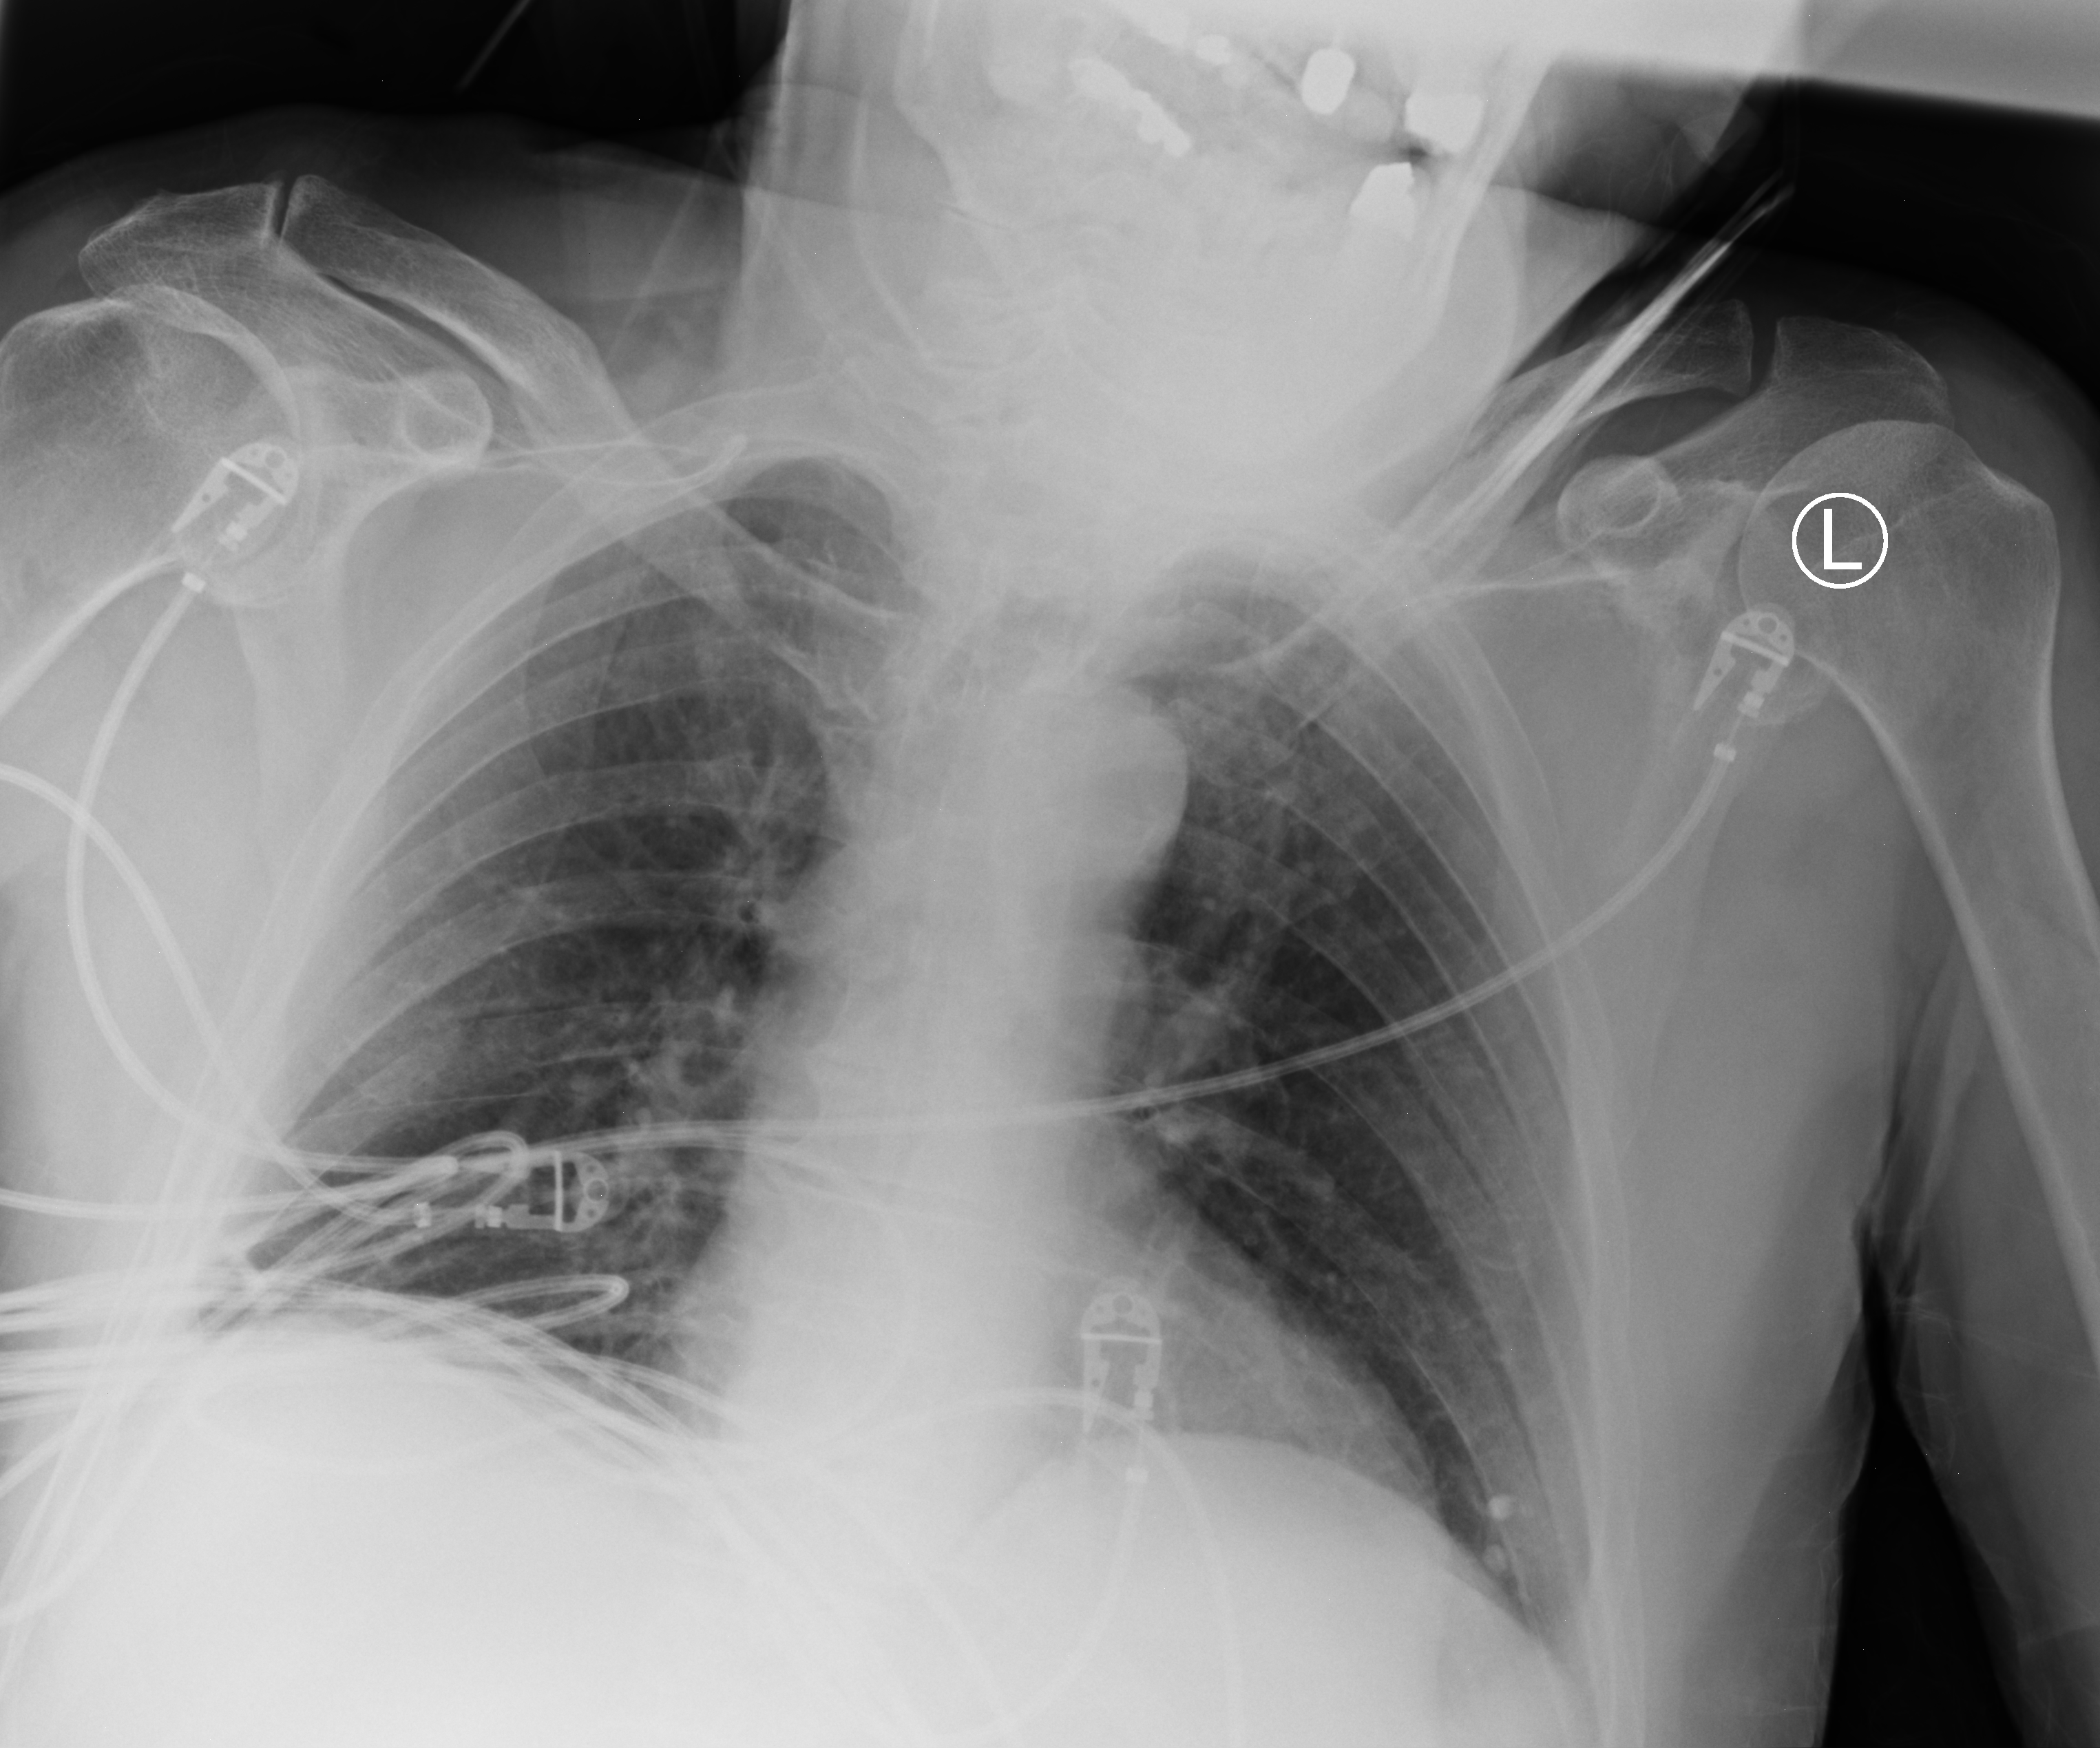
Frontal chest film.
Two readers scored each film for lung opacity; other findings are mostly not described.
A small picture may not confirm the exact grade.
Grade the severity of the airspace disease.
Both lungs are clear of ground-glass opacity and consolidation.